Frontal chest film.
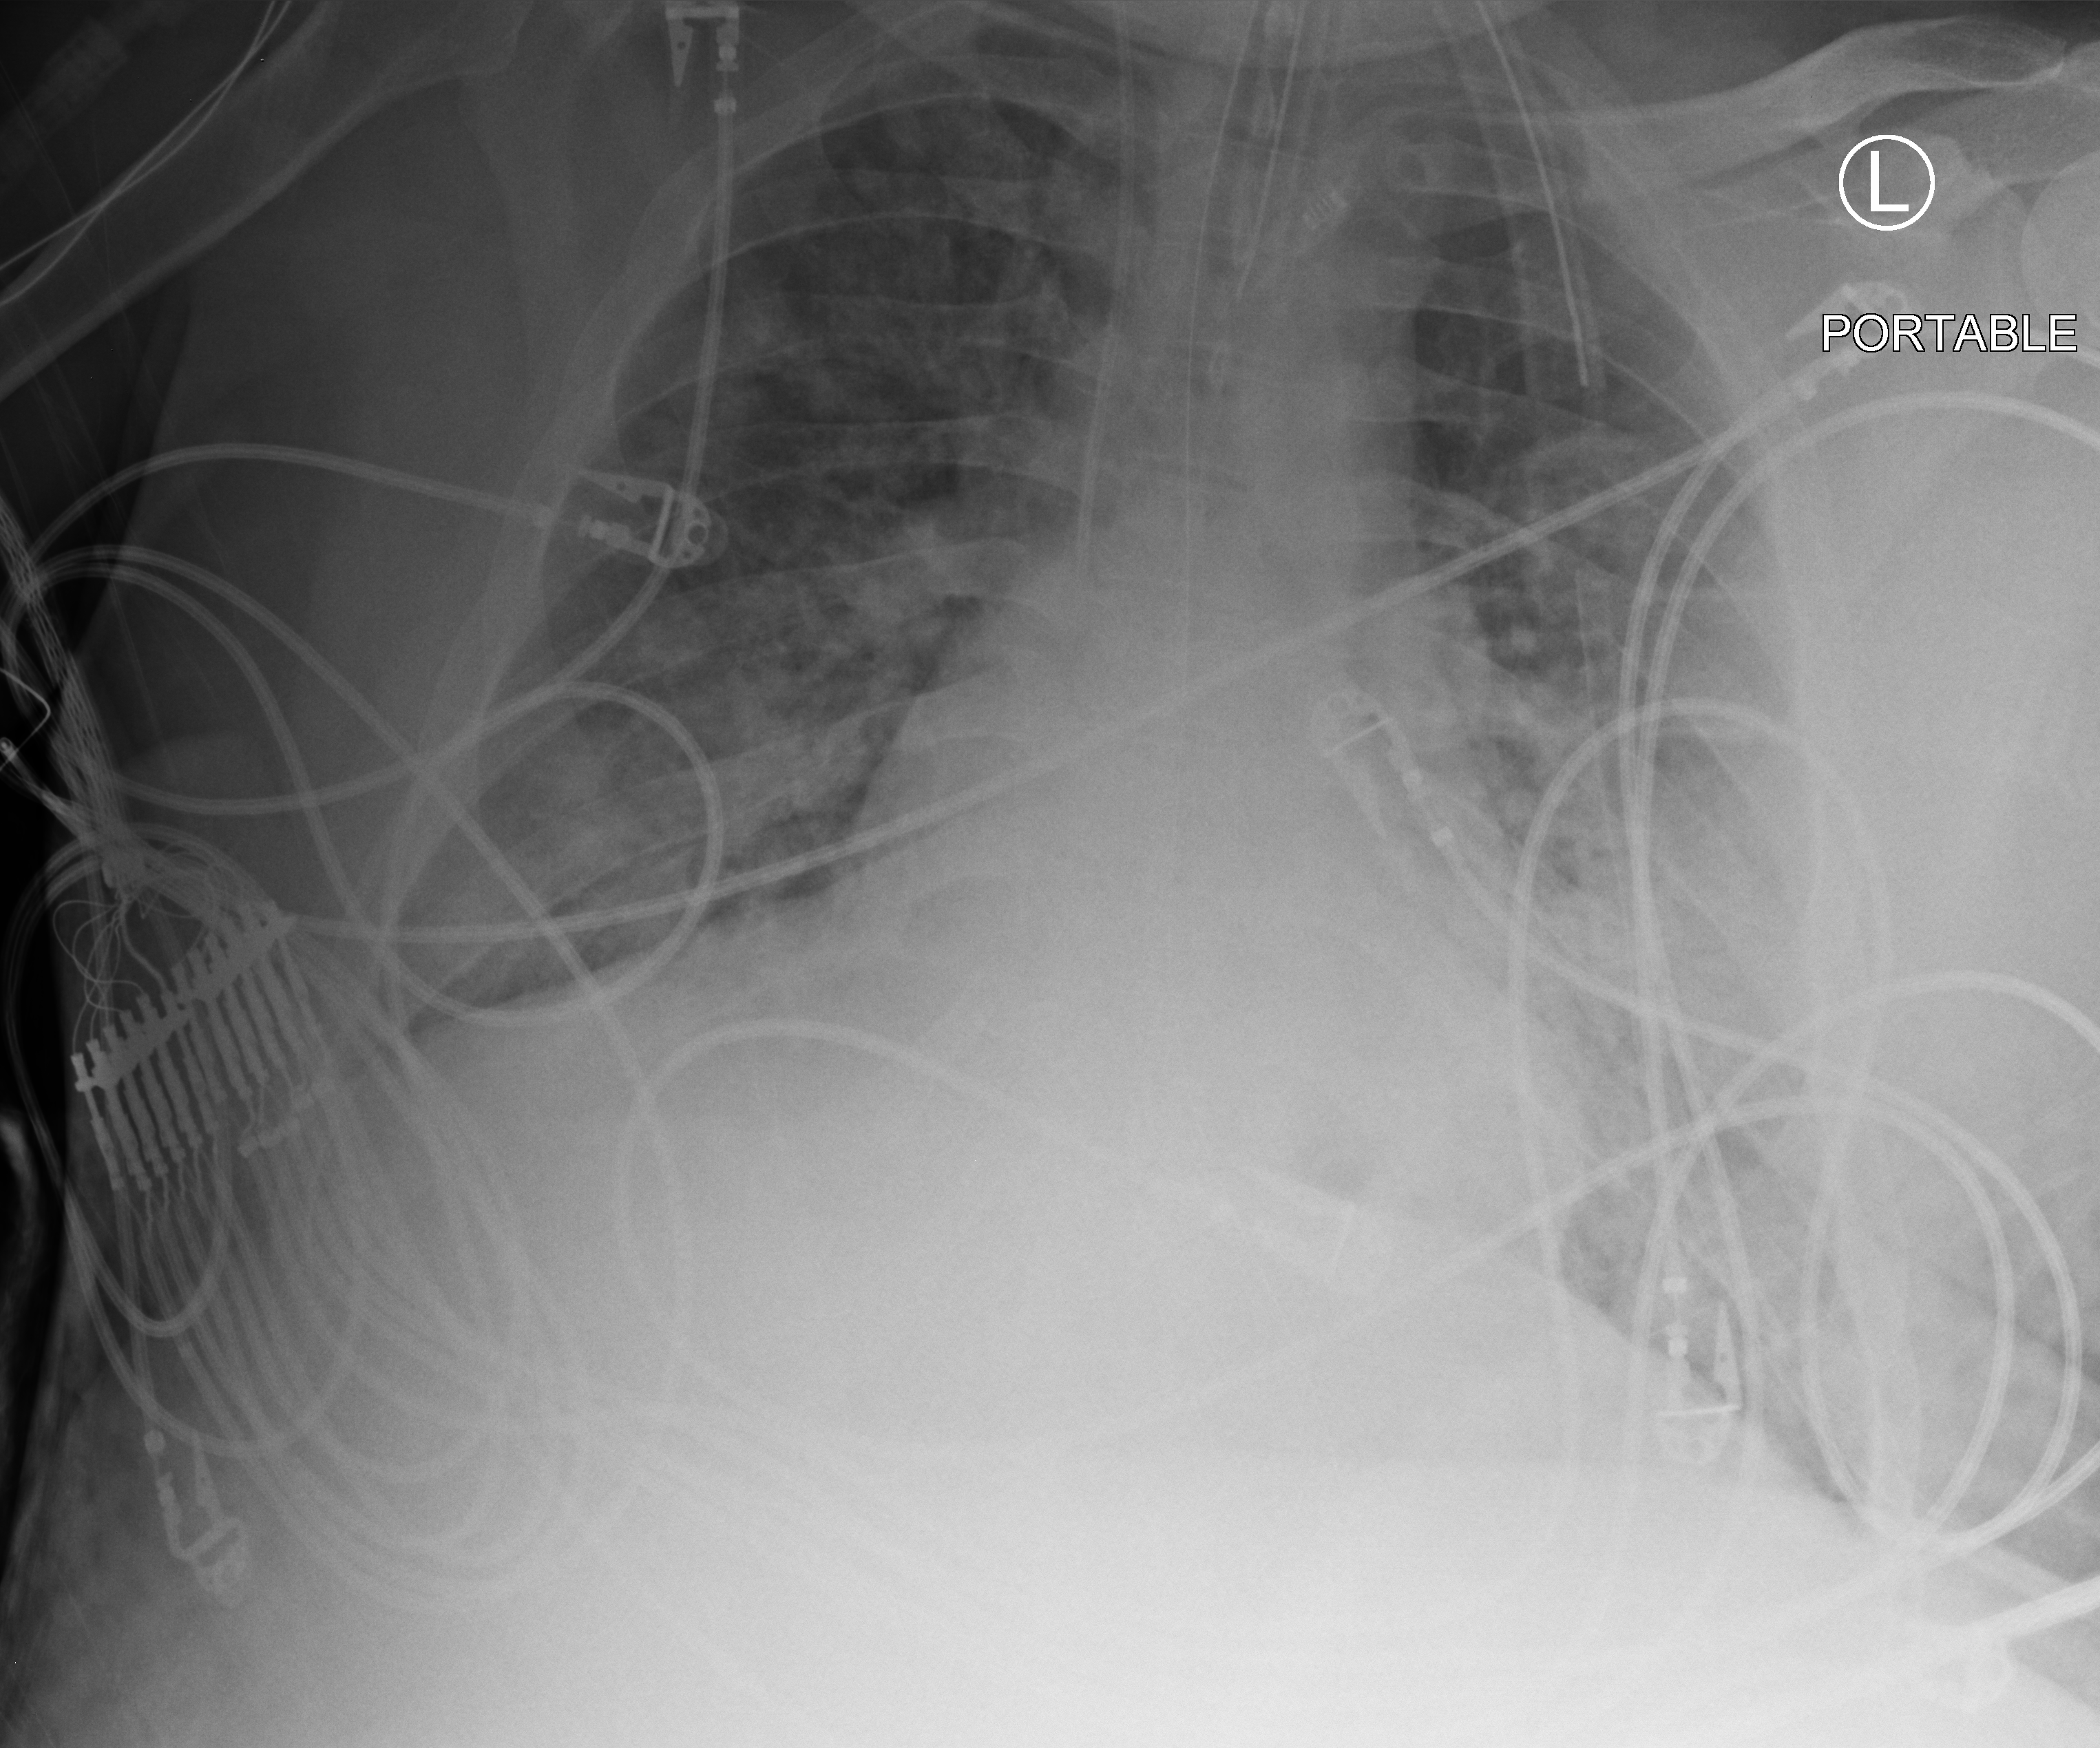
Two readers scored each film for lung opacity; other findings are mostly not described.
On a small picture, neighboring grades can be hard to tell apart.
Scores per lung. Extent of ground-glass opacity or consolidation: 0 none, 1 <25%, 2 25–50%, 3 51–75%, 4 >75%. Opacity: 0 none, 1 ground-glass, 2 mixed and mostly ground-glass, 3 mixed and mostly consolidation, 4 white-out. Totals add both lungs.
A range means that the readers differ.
Right lung extent 4, opacity 2; left lung extent 3, opacity 3. Mean totals: extent 7 of 8, opacity 5 of 8.